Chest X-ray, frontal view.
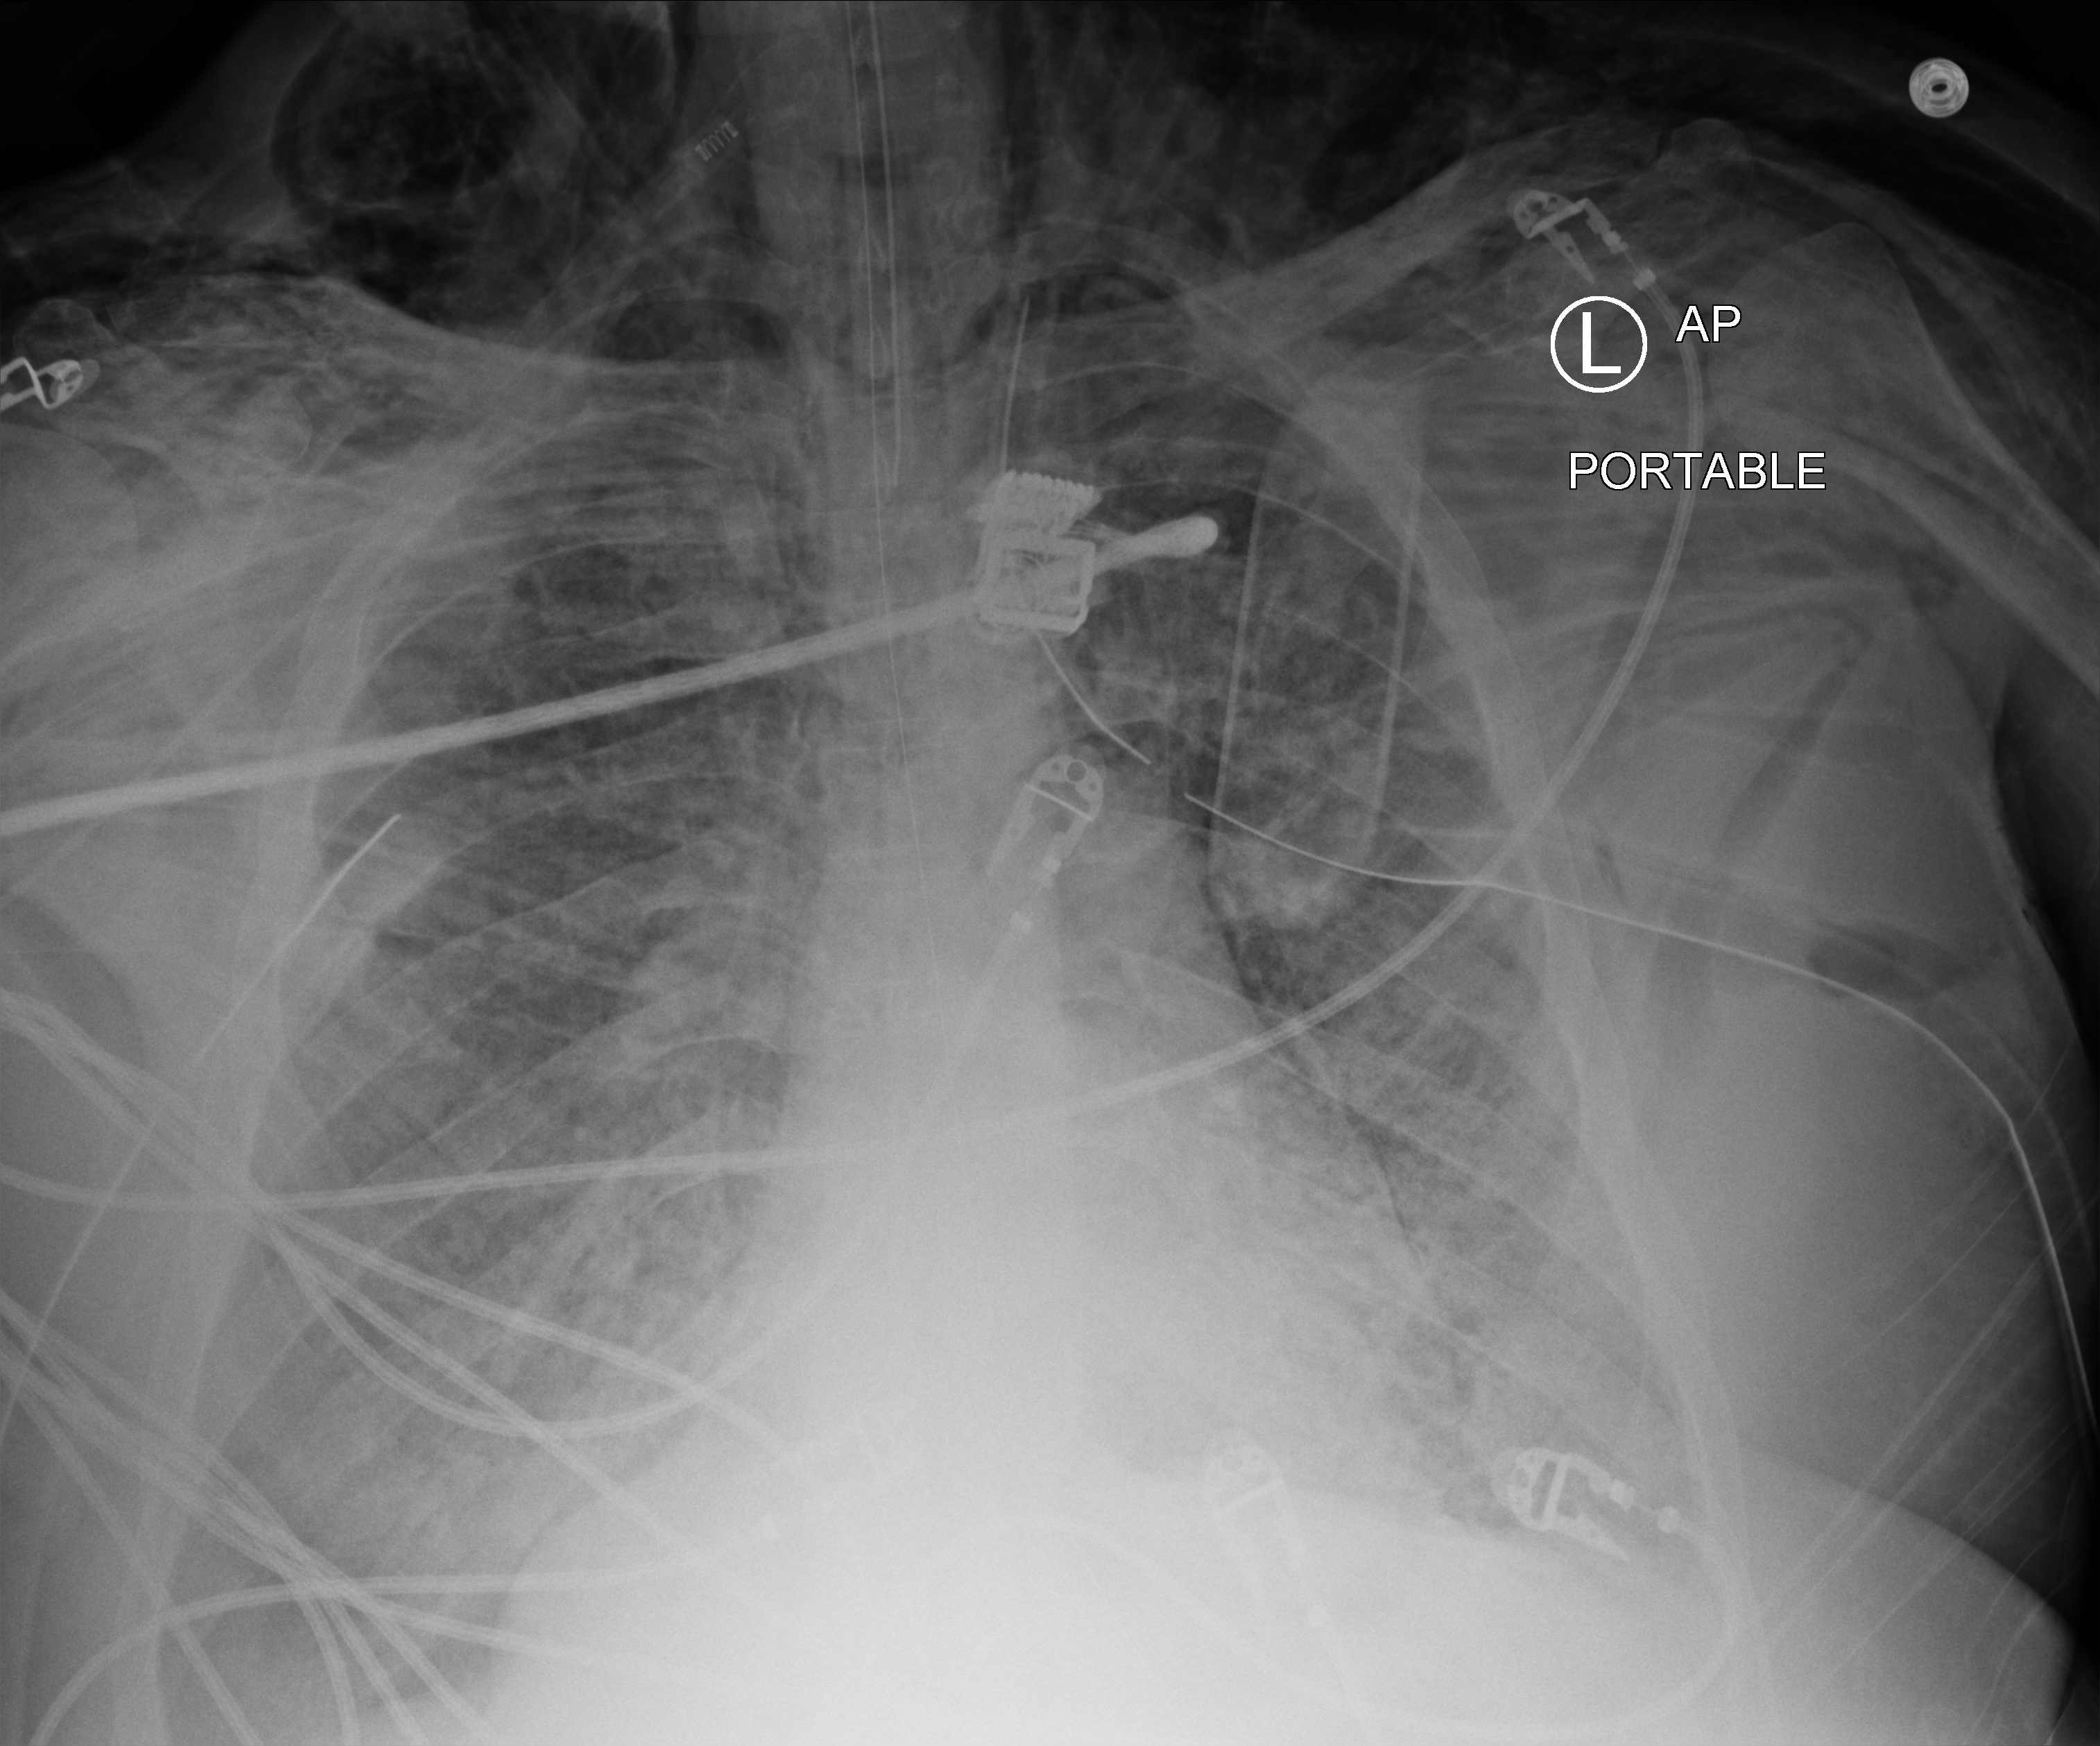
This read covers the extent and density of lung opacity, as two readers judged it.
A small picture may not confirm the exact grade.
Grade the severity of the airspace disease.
Right lung: one reader saw mixed opacity, mostly consolidation, involving over 75%; the other saw mixed opacity, mostly ground-glass, involving over 75%. Left lung: one reader saw mixed opacity, mostly consolidation, involving over 75%; the other saw mixed opacity, mostly ground-glass, involving over 75%.